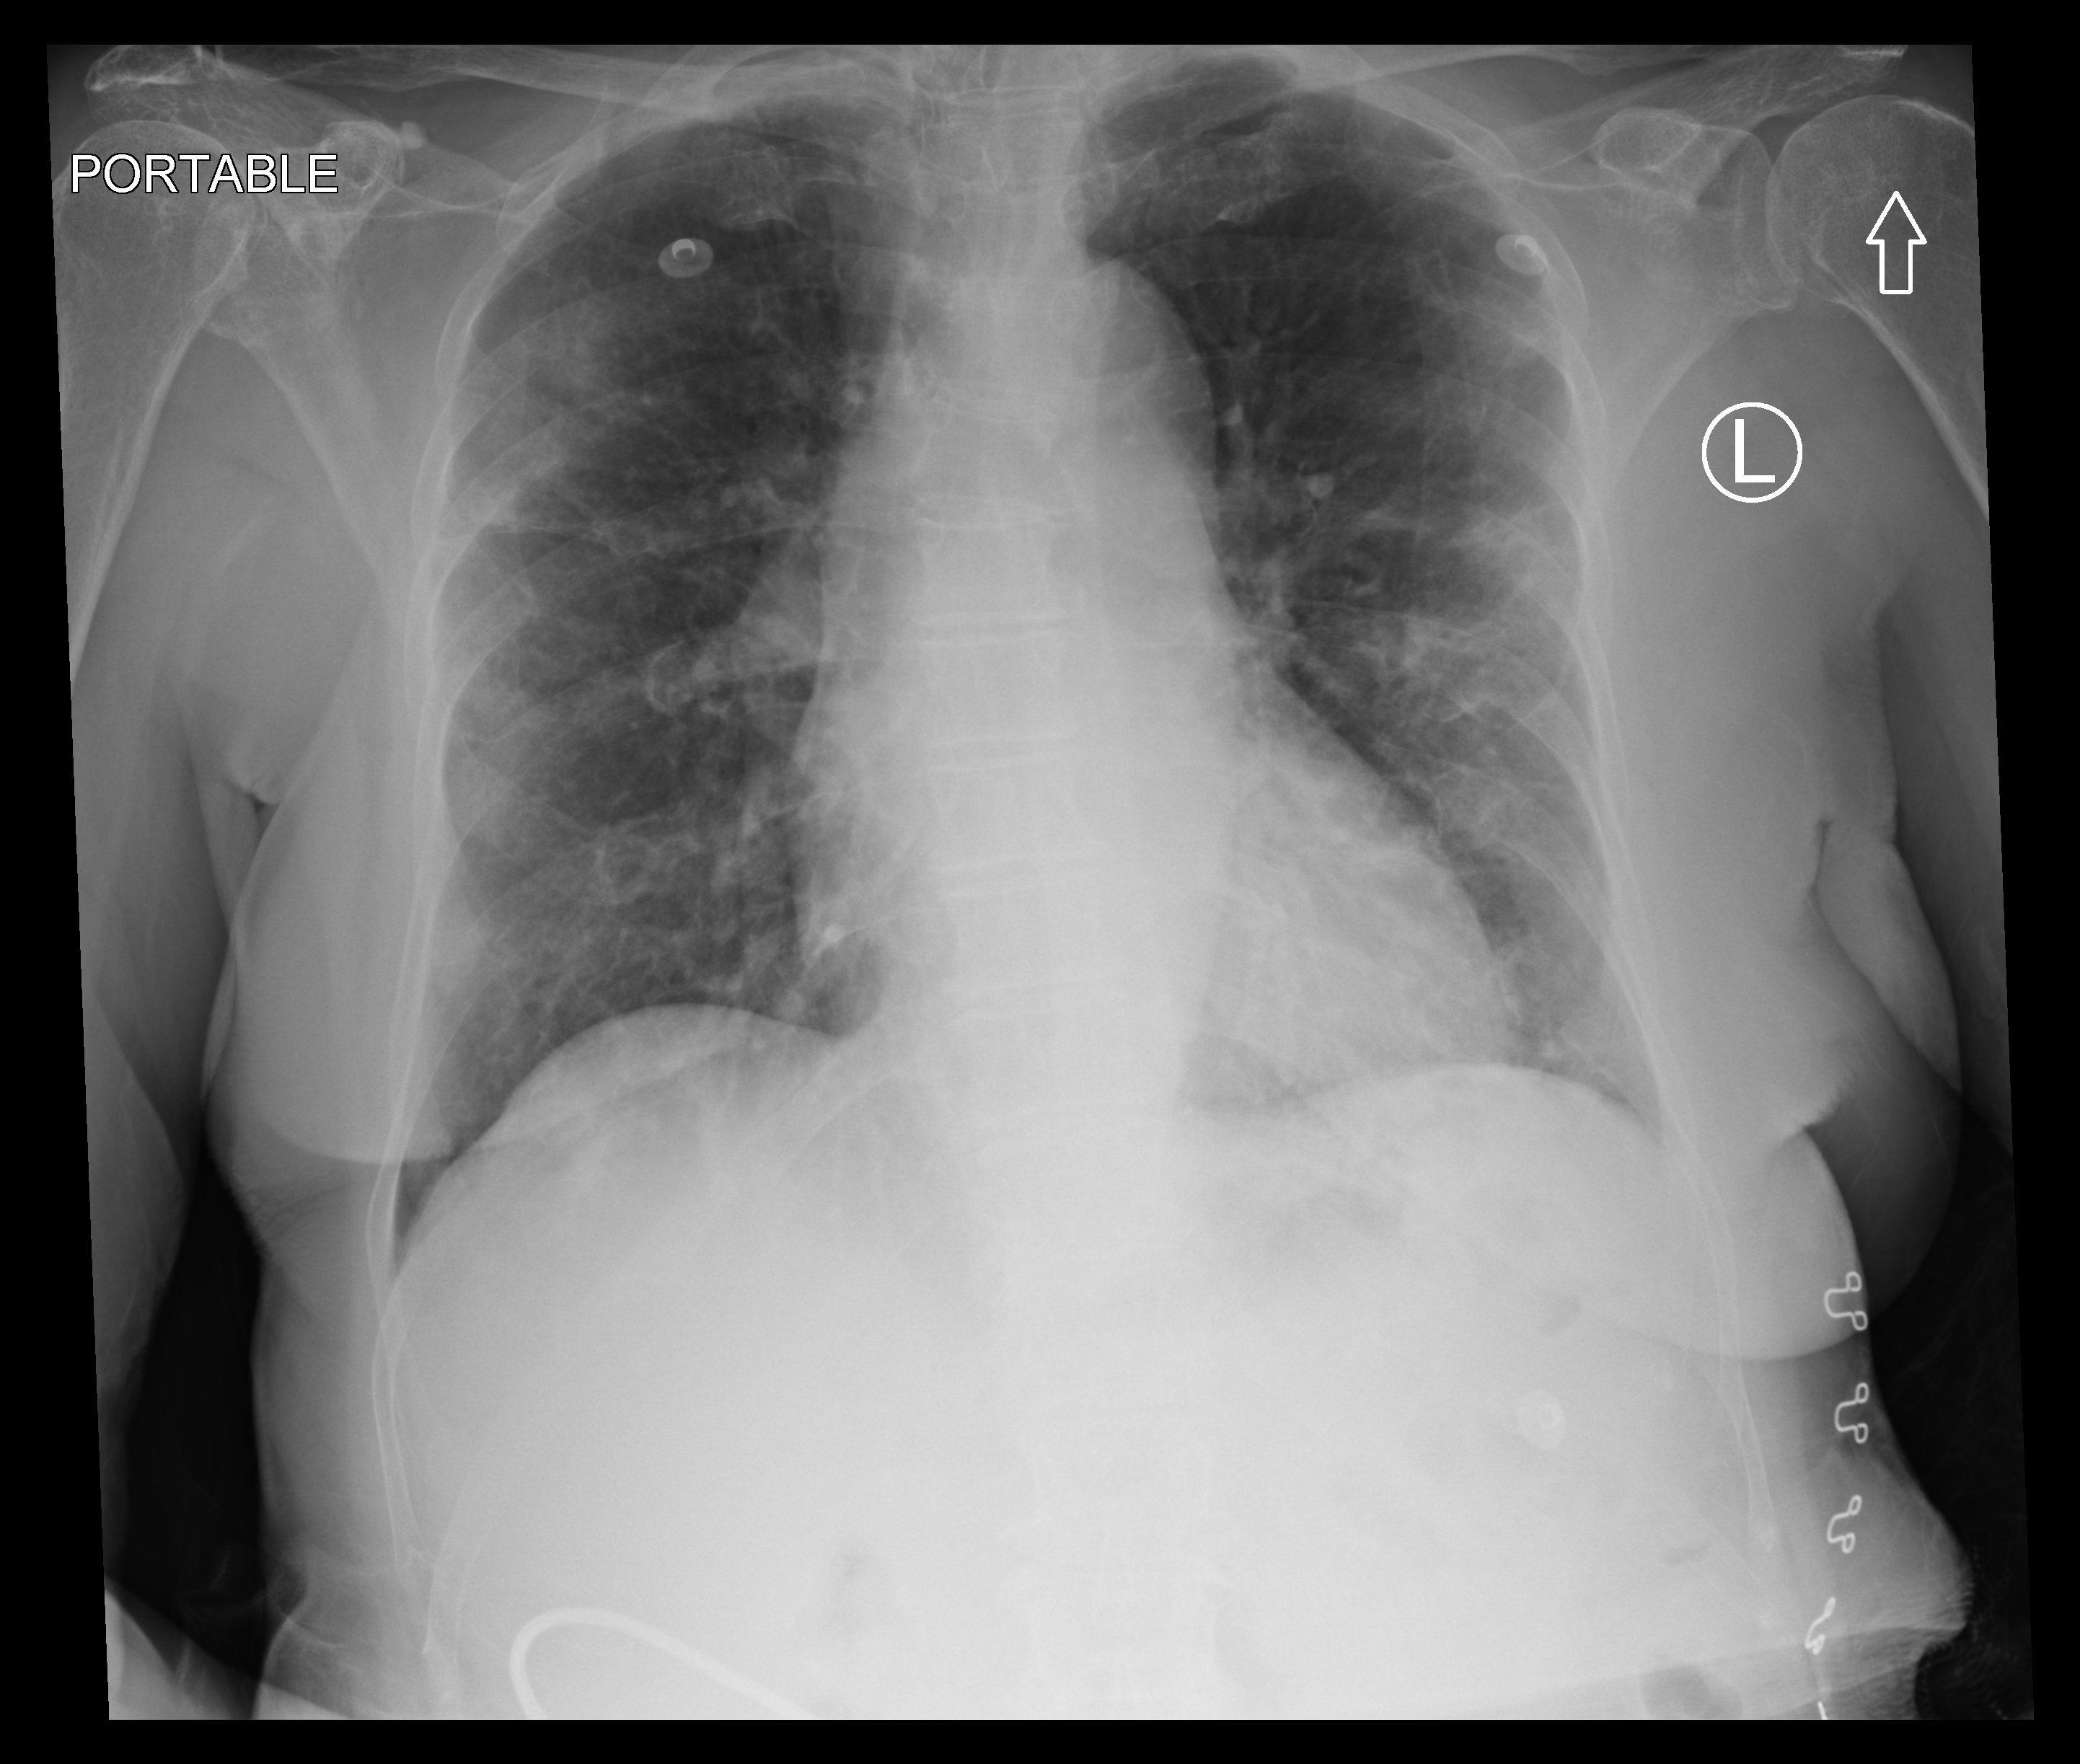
Frontal chest film.
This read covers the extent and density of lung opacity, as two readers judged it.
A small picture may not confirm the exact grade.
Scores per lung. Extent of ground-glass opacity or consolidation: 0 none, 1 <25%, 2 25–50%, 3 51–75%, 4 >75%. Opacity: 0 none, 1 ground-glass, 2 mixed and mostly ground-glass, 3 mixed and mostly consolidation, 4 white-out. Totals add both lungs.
Reader 1: extent right 3, left 3 (total 6); opacity right 2, left 2 (total 4).
Reader 2: extent right 2, left 3 (total 5); opacity right 2, left 2 (total 4).